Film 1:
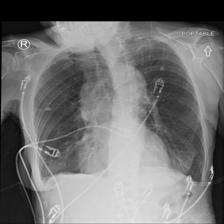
Frontal chest radiograph.
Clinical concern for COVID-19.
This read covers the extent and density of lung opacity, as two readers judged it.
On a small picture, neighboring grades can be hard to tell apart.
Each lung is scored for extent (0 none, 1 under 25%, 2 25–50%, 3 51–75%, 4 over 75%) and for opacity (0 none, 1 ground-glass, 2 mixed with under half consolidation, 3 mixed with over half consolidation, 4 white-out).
{"reads": [{"right_extent": 0, "right_opacity": 0, "left_extent": 0, "left_opacity": 0}, {"right_extent": 0, "right_opacity": 0, "left_extent": 0, "left_opacity": 0}]}
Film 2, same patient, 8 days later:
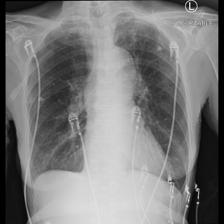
{"reads": [{"right_extent": 0, "right_opacity": 0, "left_extent": 1, "left_opacity": 1}, {"right_extent": 1, "right_opacity": 1, "left_extent": 1, "left_opacity": 1}]}
From the first film to the last, mean total extent rose from 0 to 1.5 of 8.